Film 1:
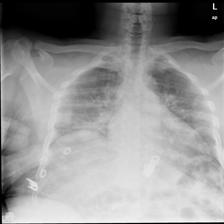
Chest X-ray, frontal view.
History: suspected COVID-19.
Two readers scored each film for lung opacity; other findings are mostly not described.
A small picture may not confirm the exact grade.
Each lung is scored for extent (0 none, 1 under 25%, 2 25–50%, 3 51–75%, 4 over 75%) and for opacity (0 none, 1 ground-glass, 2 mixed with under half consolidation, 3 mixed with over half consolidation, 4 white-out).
Reader 1: extent right 3, left 2 (total 5); opacity right 2, left 2 (total 4).
Reader 2: extent right 3, left 3 (total 6); opacity right 2, left 2 (total 4).
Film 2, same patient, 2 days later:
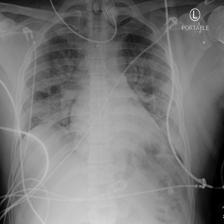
Reader 1: extent right 3, left 3 (total 6); opacity right 2, left 2 (total 4).
Reader 2: extent right 3, left 3 (total 6); opacity right 2, left 2 (total 4).
From the first film to the last, mean total extent rose from 5.5 to 6 of 8.